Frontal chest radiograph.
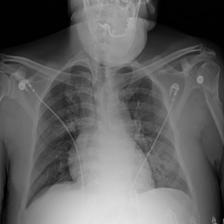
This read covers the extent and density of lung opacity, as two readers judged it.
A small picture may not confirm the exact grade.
Right lung: clear to one reader; ground-glass opacity involving under 25% to the other. Left lung: one reader saw ground-glass opacity, involving under 25%; the other saw ground-glass opacity, involving 51–75%.